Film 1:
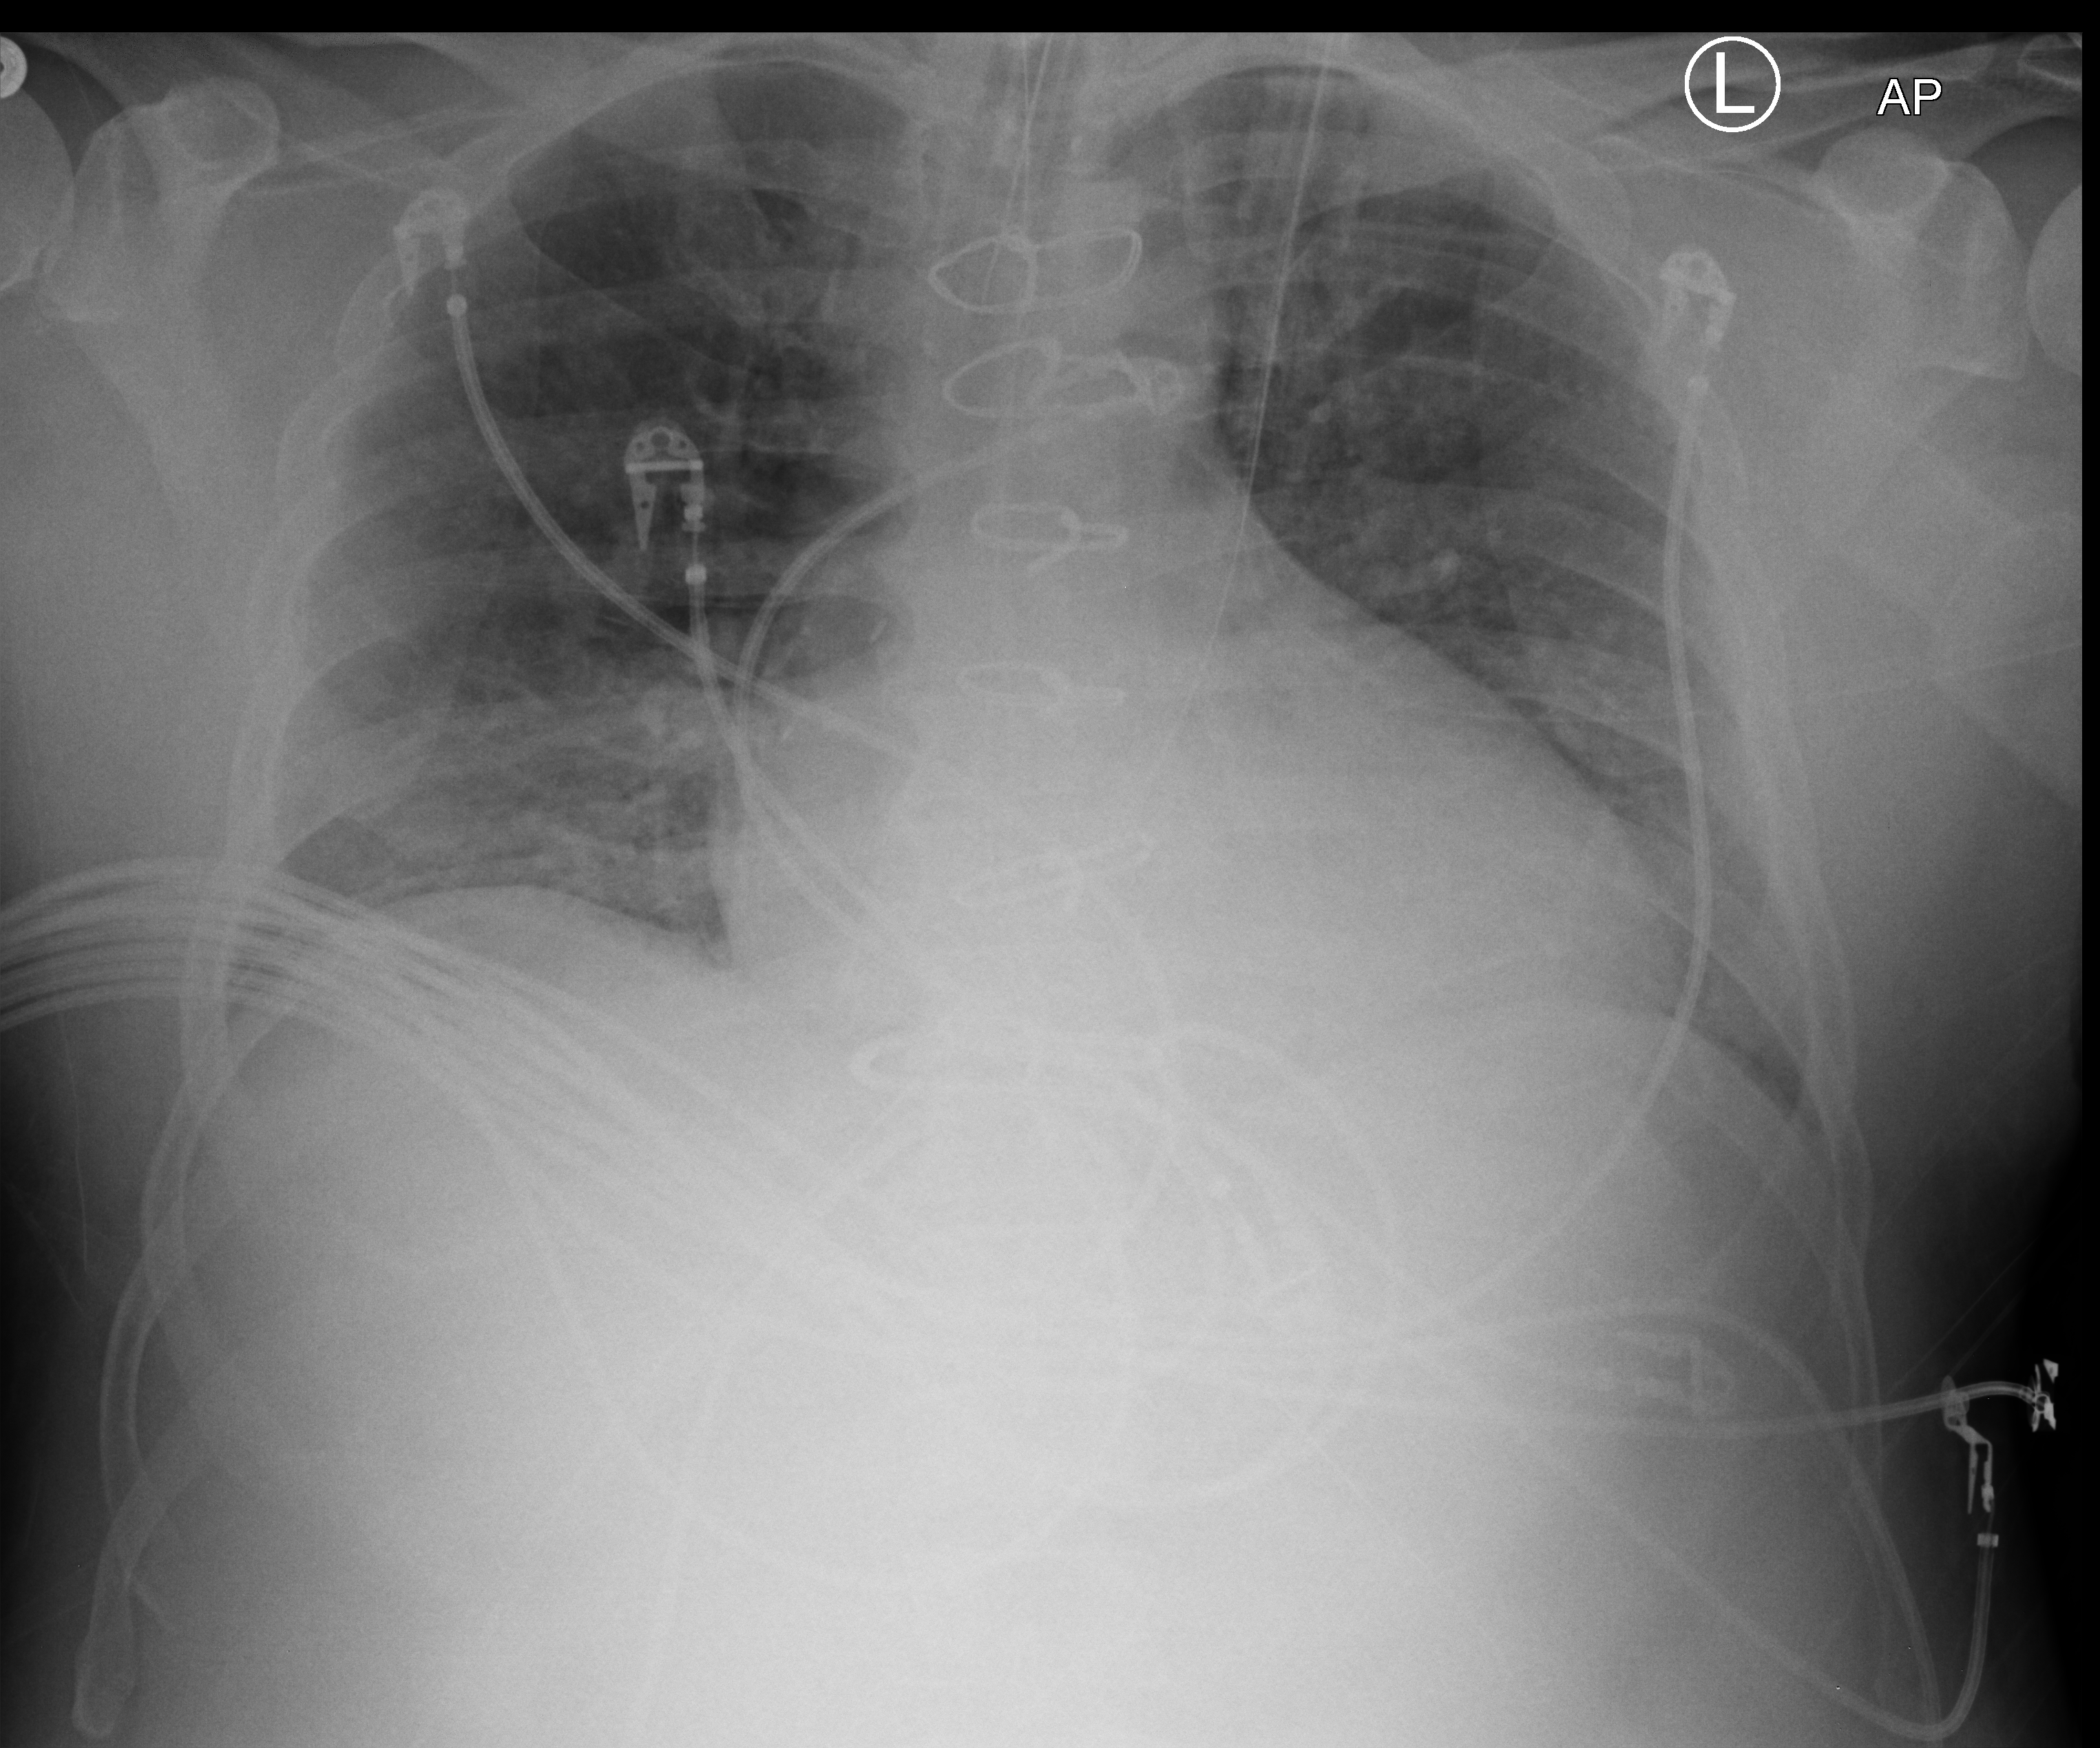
Frontal chest radiograph.
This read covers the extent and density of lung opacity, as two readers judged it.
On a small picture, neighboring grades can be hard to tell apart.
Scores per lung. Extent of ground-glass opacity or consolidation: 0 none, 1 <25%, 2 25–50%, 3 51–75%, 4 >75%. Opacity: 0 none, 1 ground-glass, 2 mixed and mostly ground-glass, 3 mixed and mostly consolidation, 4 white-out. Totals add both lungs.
Reader 1: extent right 2, left 2 (total 4); opacity right 1, left 1 (total 2).
Reader 2: extent right 2, left 2 (total 4); opacity right 1, left 1 (total 2).
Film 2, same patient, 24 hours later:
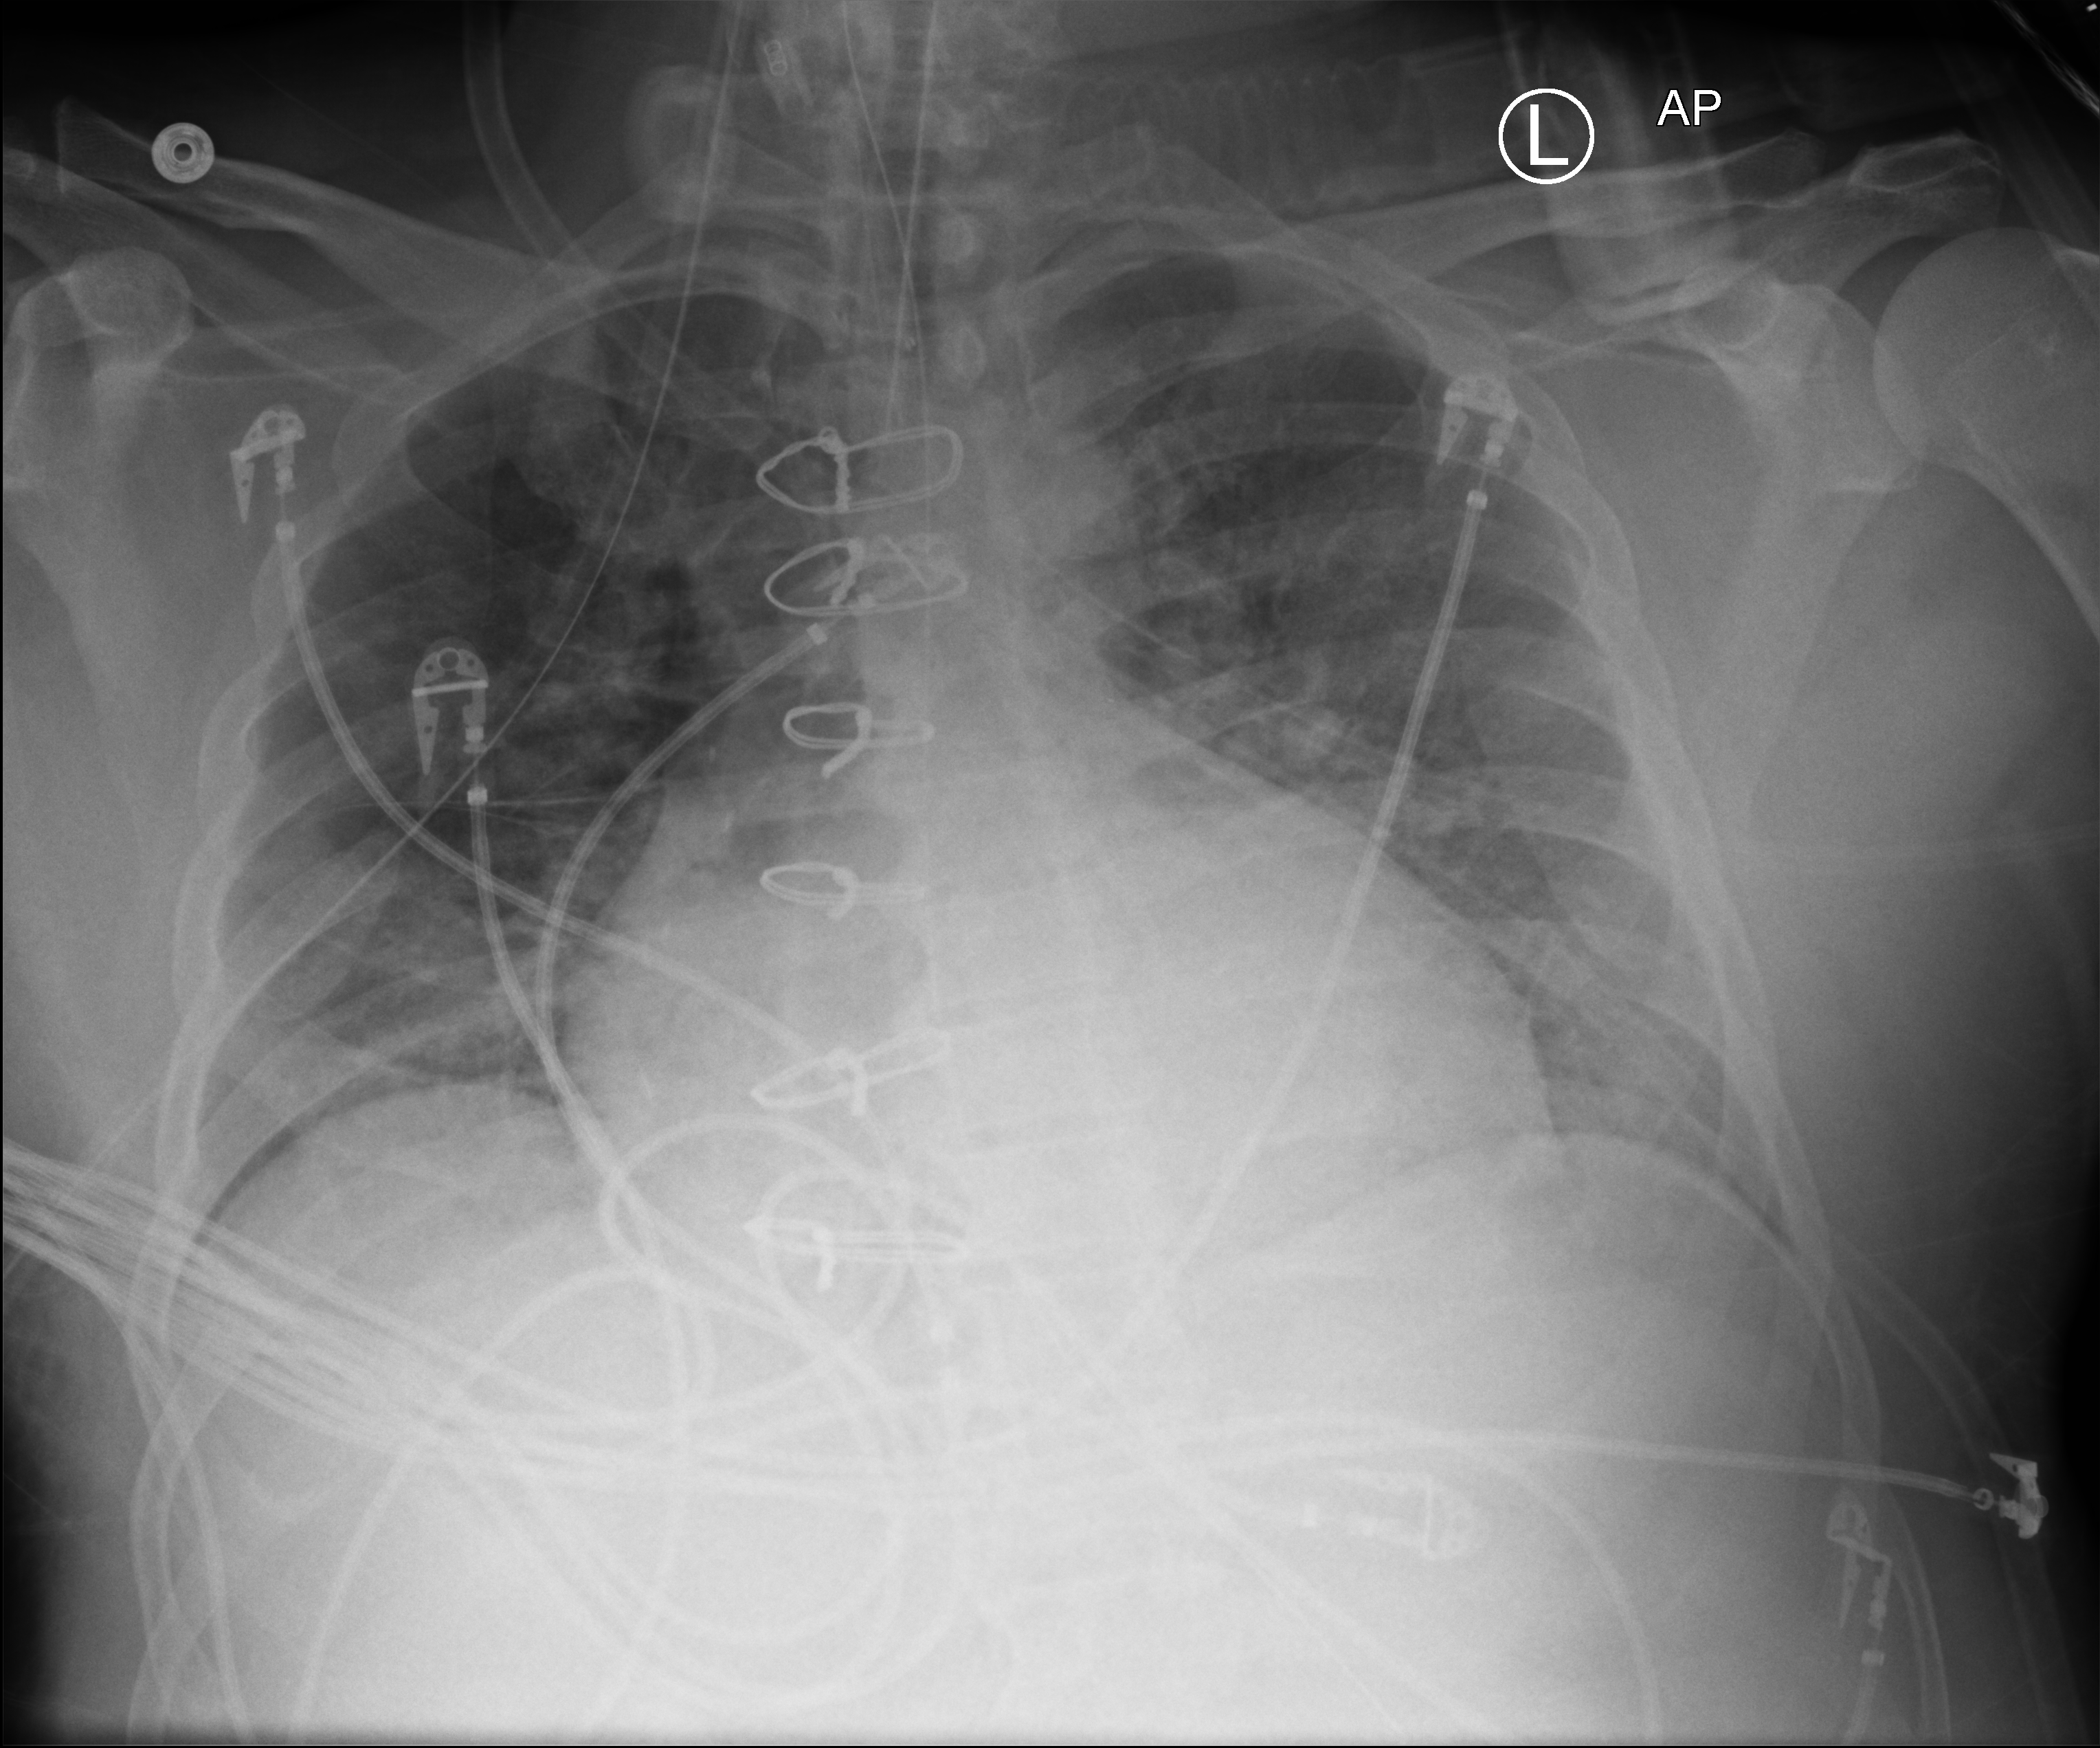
Reader 1: extent right 2, left 2 (total 4); opacity right 1, left 1 (total 2).
Reader 2: extent right 2, left 3 (total 5); opacity right 1, left 1 (total 2).
From the first film to the last, mean total extent rose from 4 to 4.5 of 8.